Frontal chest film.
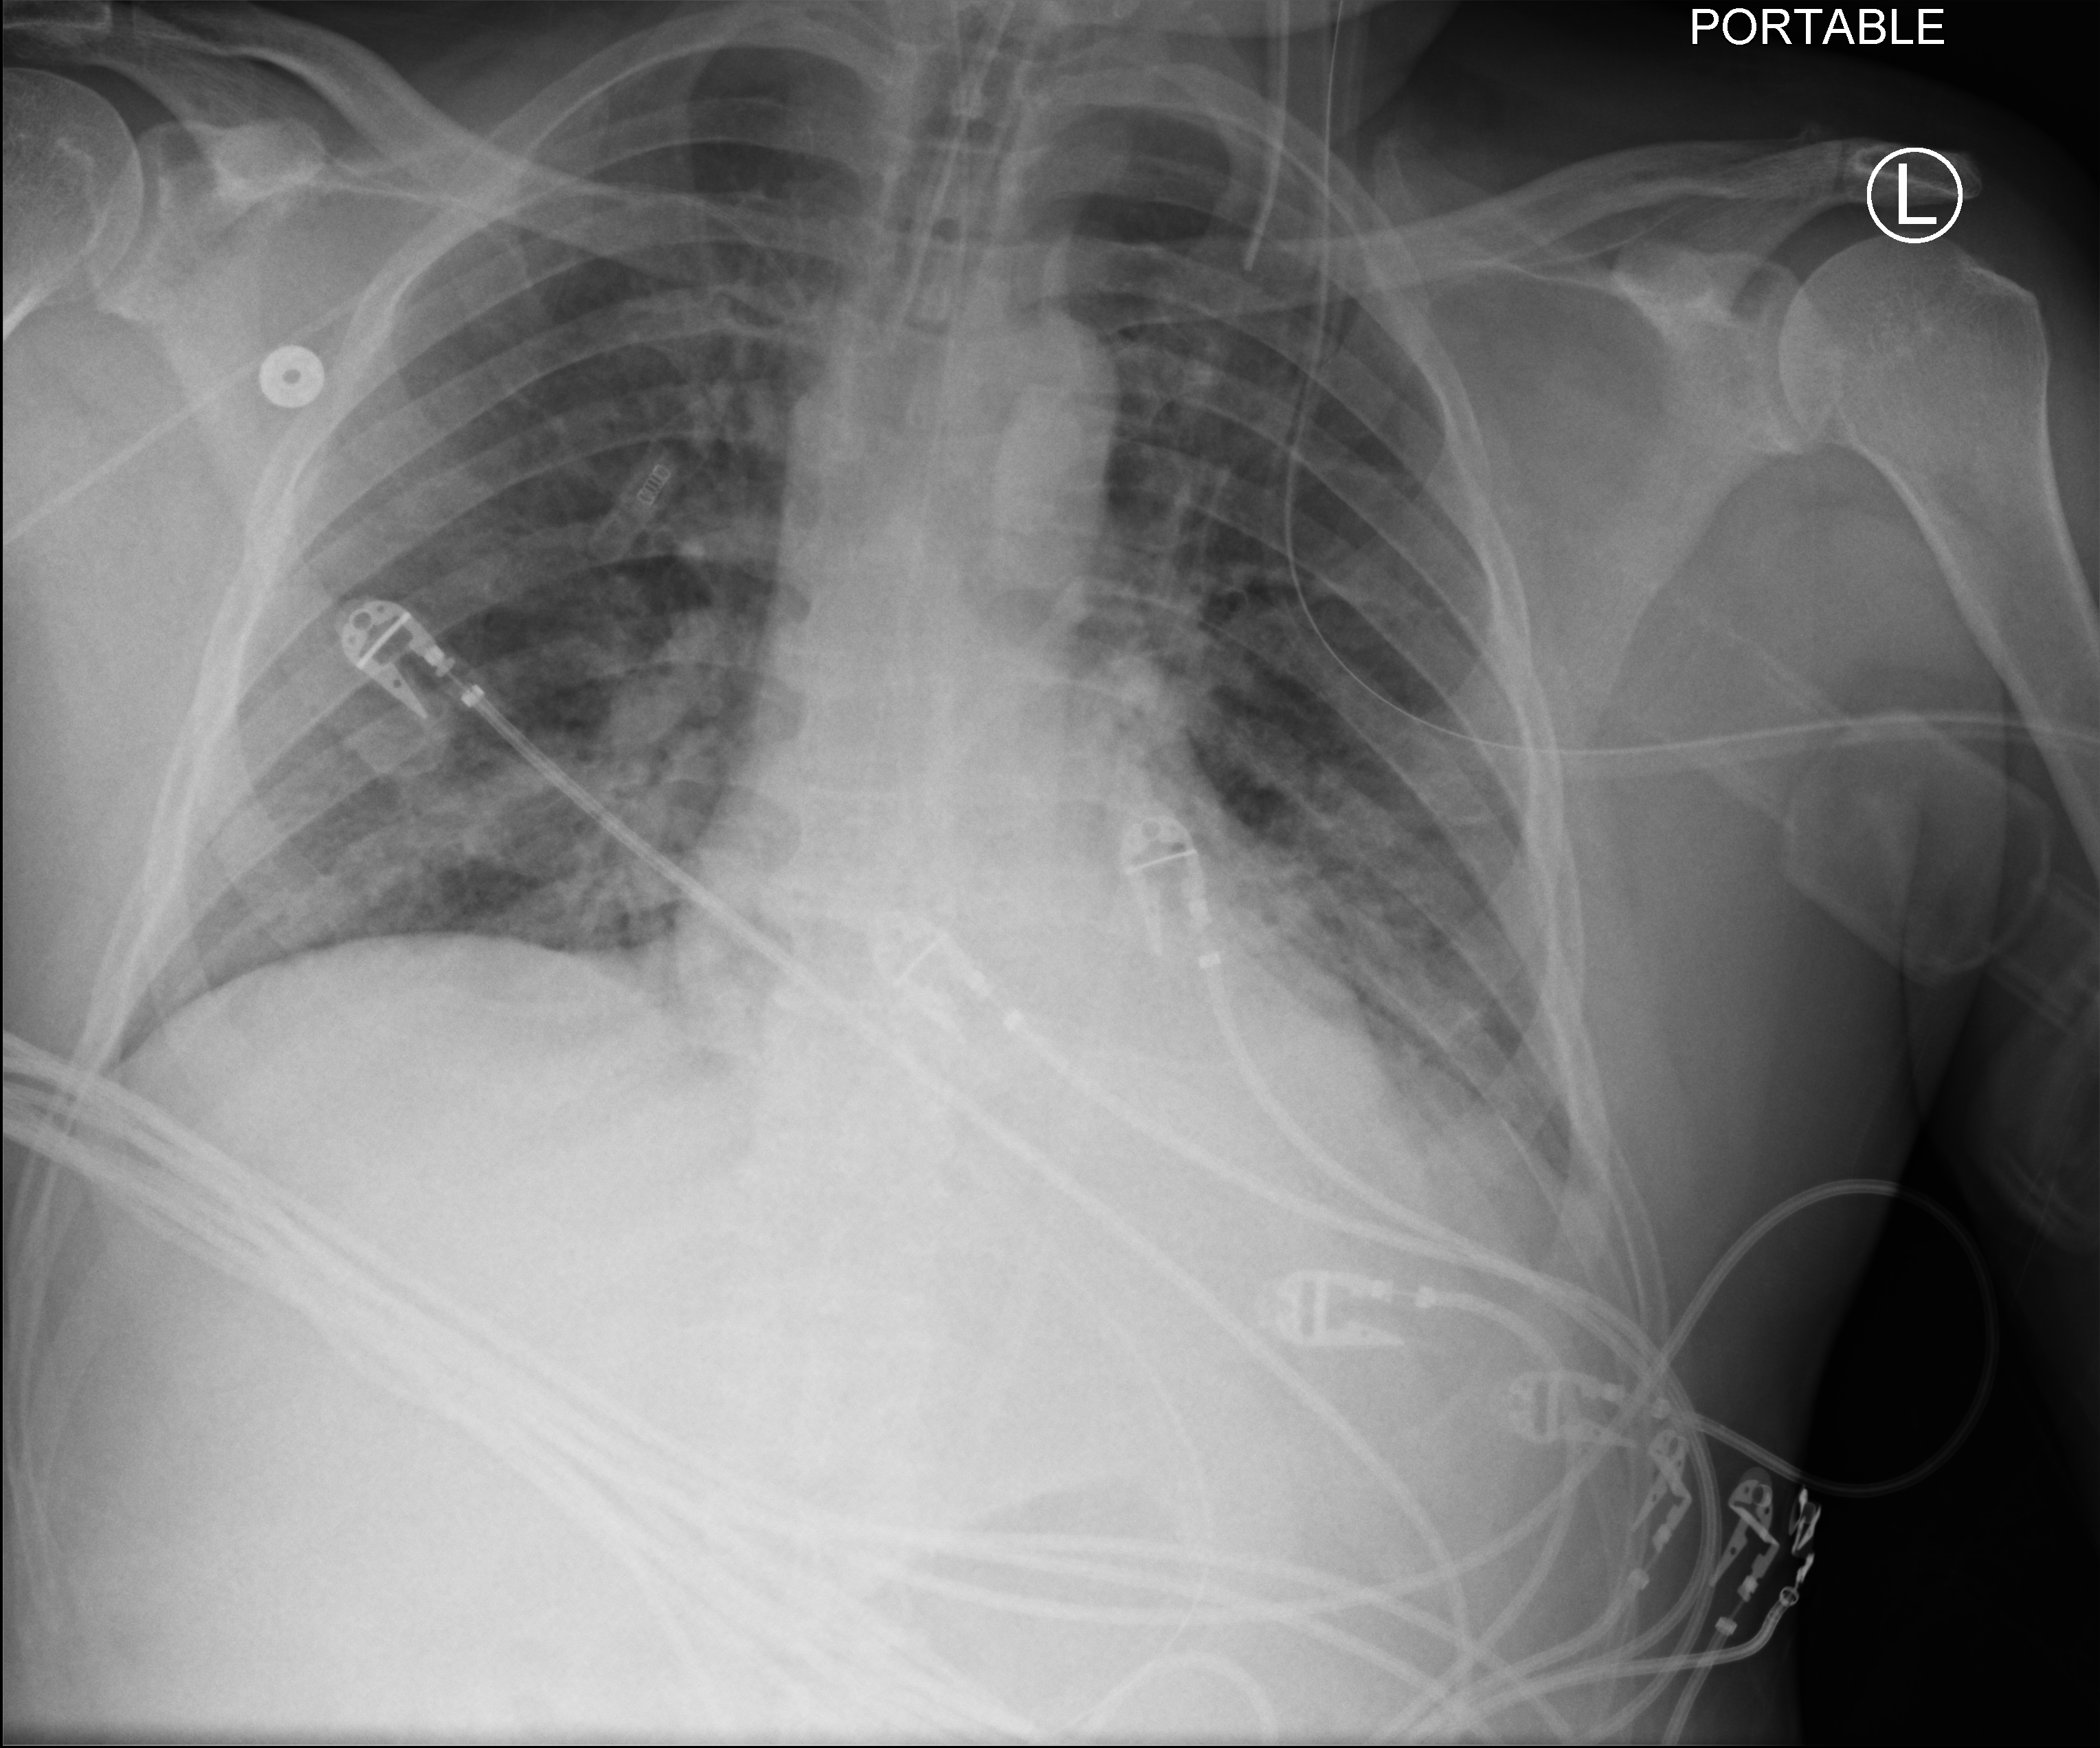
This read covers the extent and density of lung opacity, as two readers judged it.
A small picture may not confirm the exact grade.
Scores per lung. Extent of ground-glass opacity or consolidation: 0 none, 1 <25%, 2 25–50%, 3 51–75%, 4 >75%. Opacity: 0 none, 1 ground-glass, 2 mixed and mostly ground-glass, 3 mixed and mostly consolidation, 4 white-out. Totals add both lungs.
Reader 1: extent right 3, left 3 (total 6); opacity right 2, left 3 (total 5).
Reader 2: extent right 3, left 3 (total 6); opacity right 2, left 2 (total 4).